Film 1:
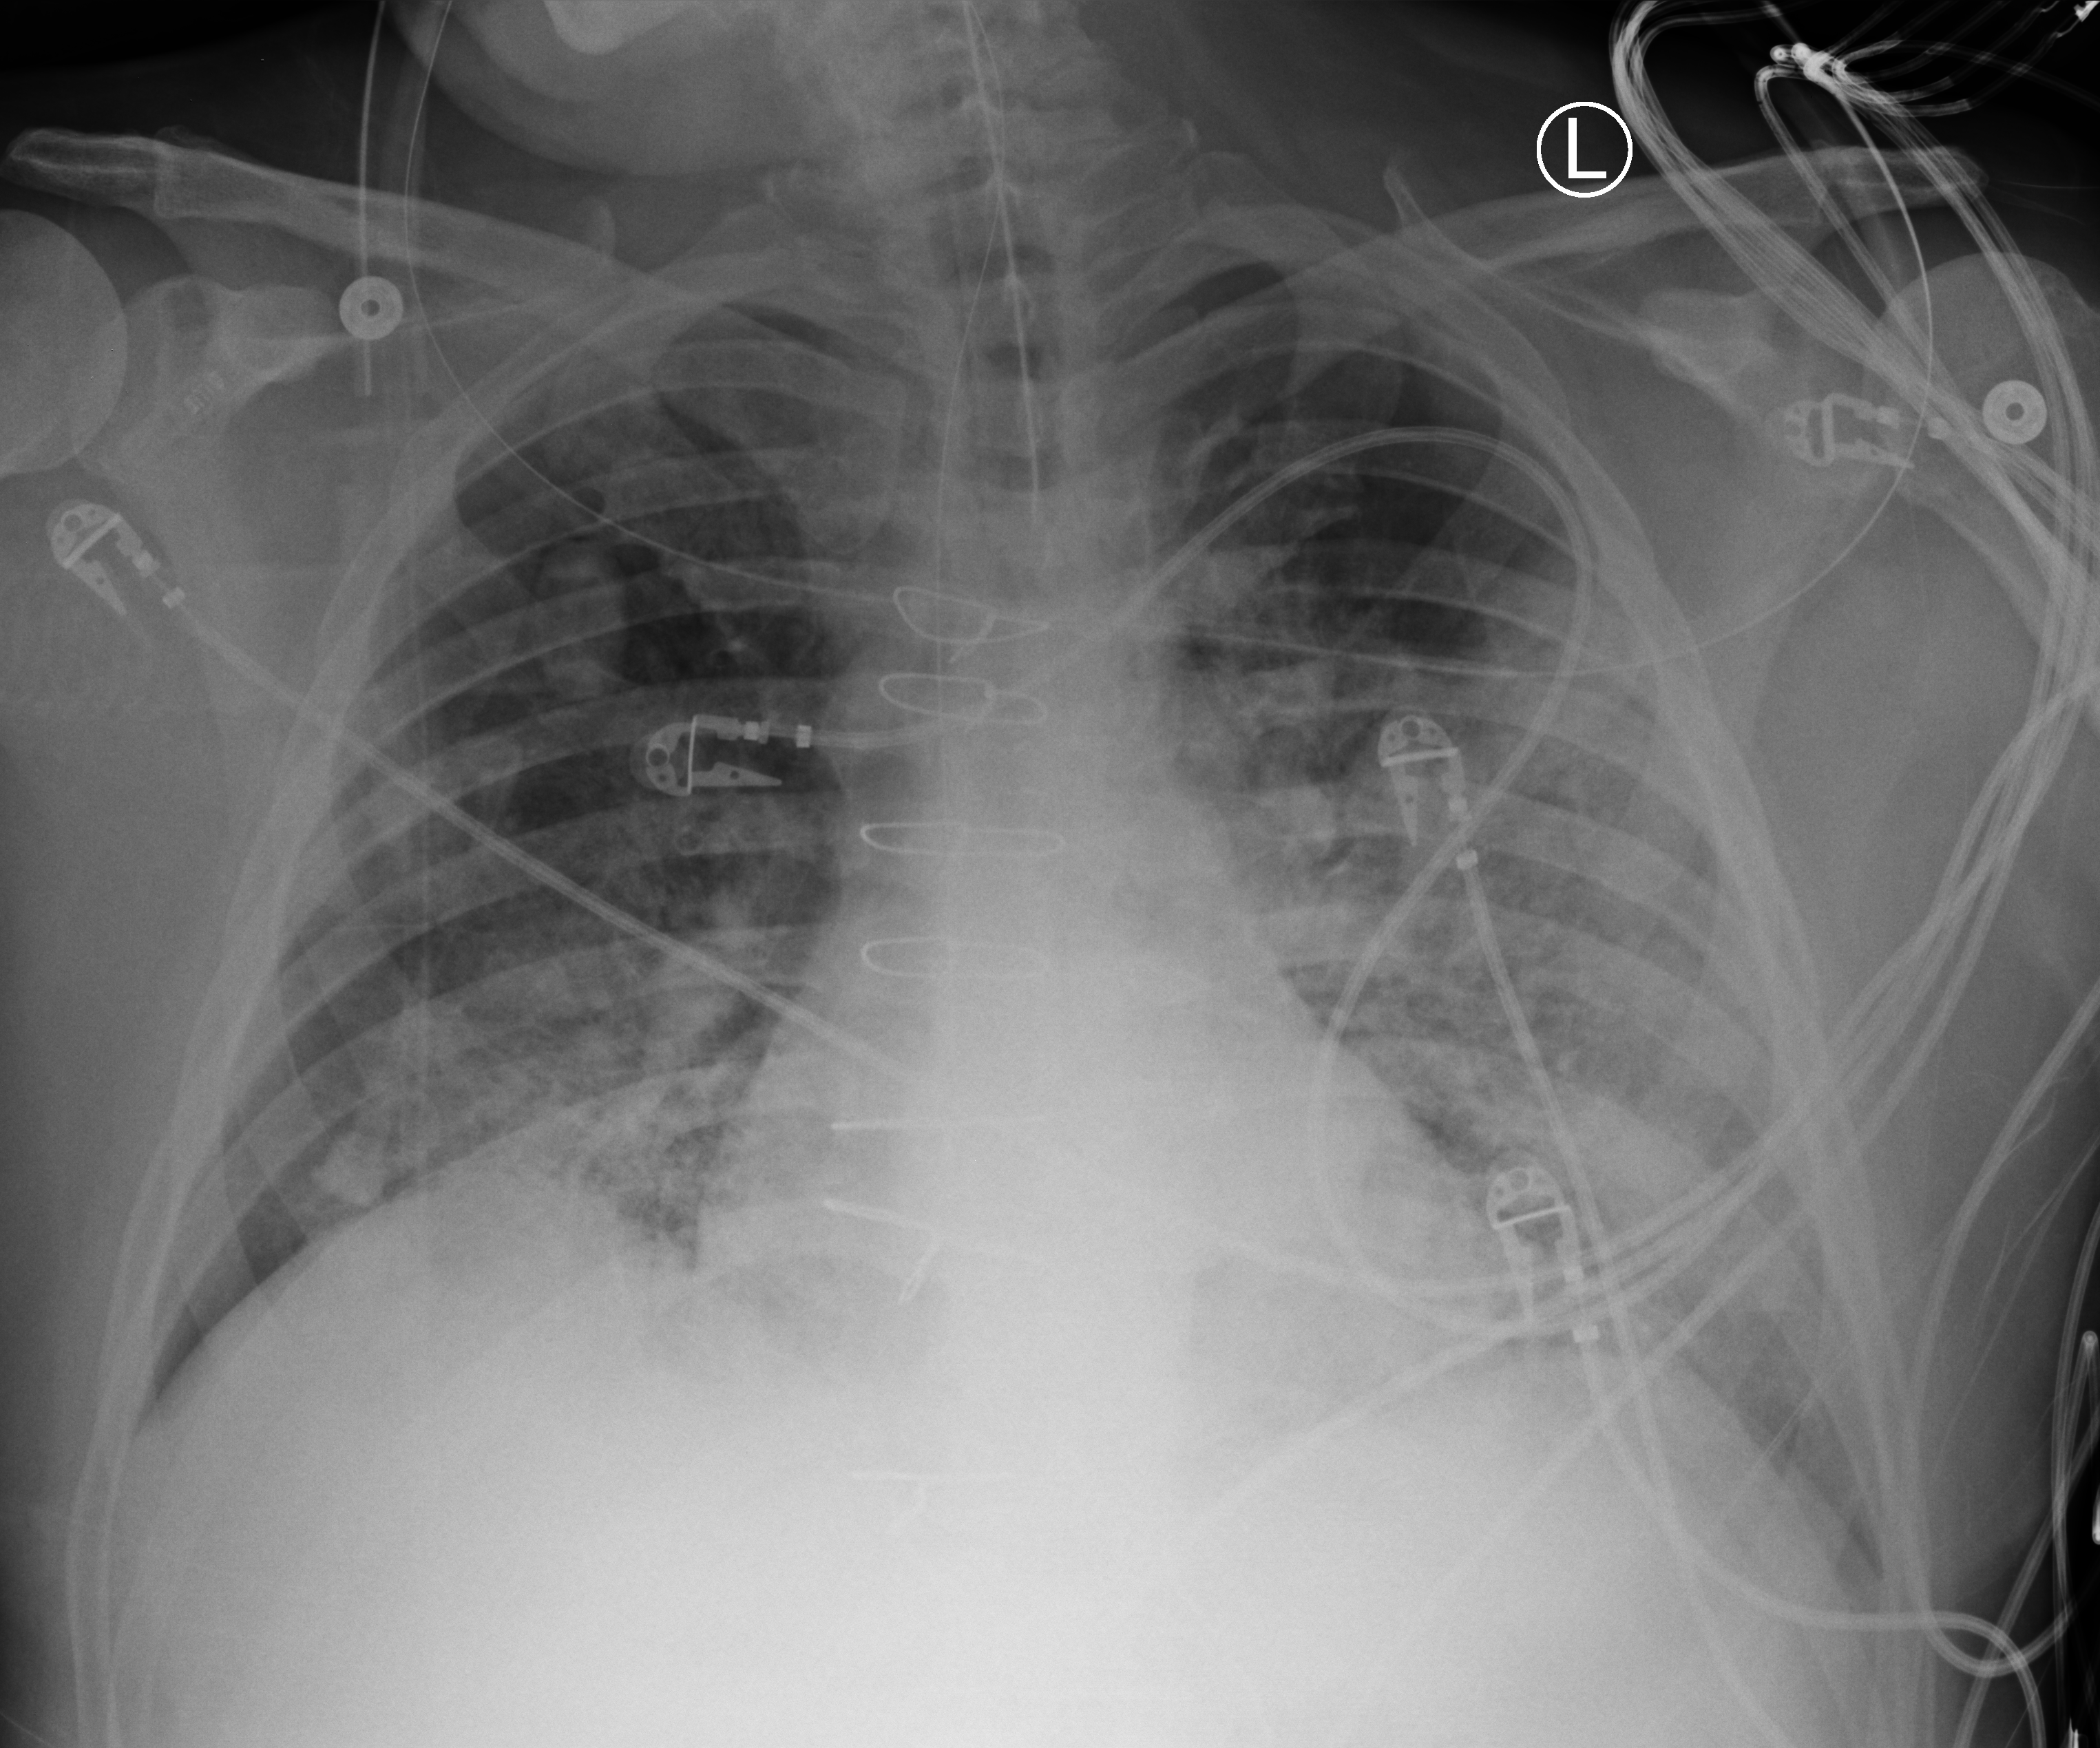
Frontal chest film.
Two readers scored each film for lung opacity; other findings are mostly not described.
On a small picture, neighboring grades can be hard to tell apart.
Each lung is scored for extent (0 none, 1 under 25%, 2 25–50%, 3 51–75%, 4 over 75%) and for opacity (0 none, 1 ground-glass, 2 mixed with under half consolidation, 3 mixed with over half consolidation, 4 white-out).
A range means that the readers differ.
Right lung extent 1–2, opacity 1–2; left lung extent 3, opacity 1–2. Mean totals: extent 4.5 of 8, opacity 3 of 8.
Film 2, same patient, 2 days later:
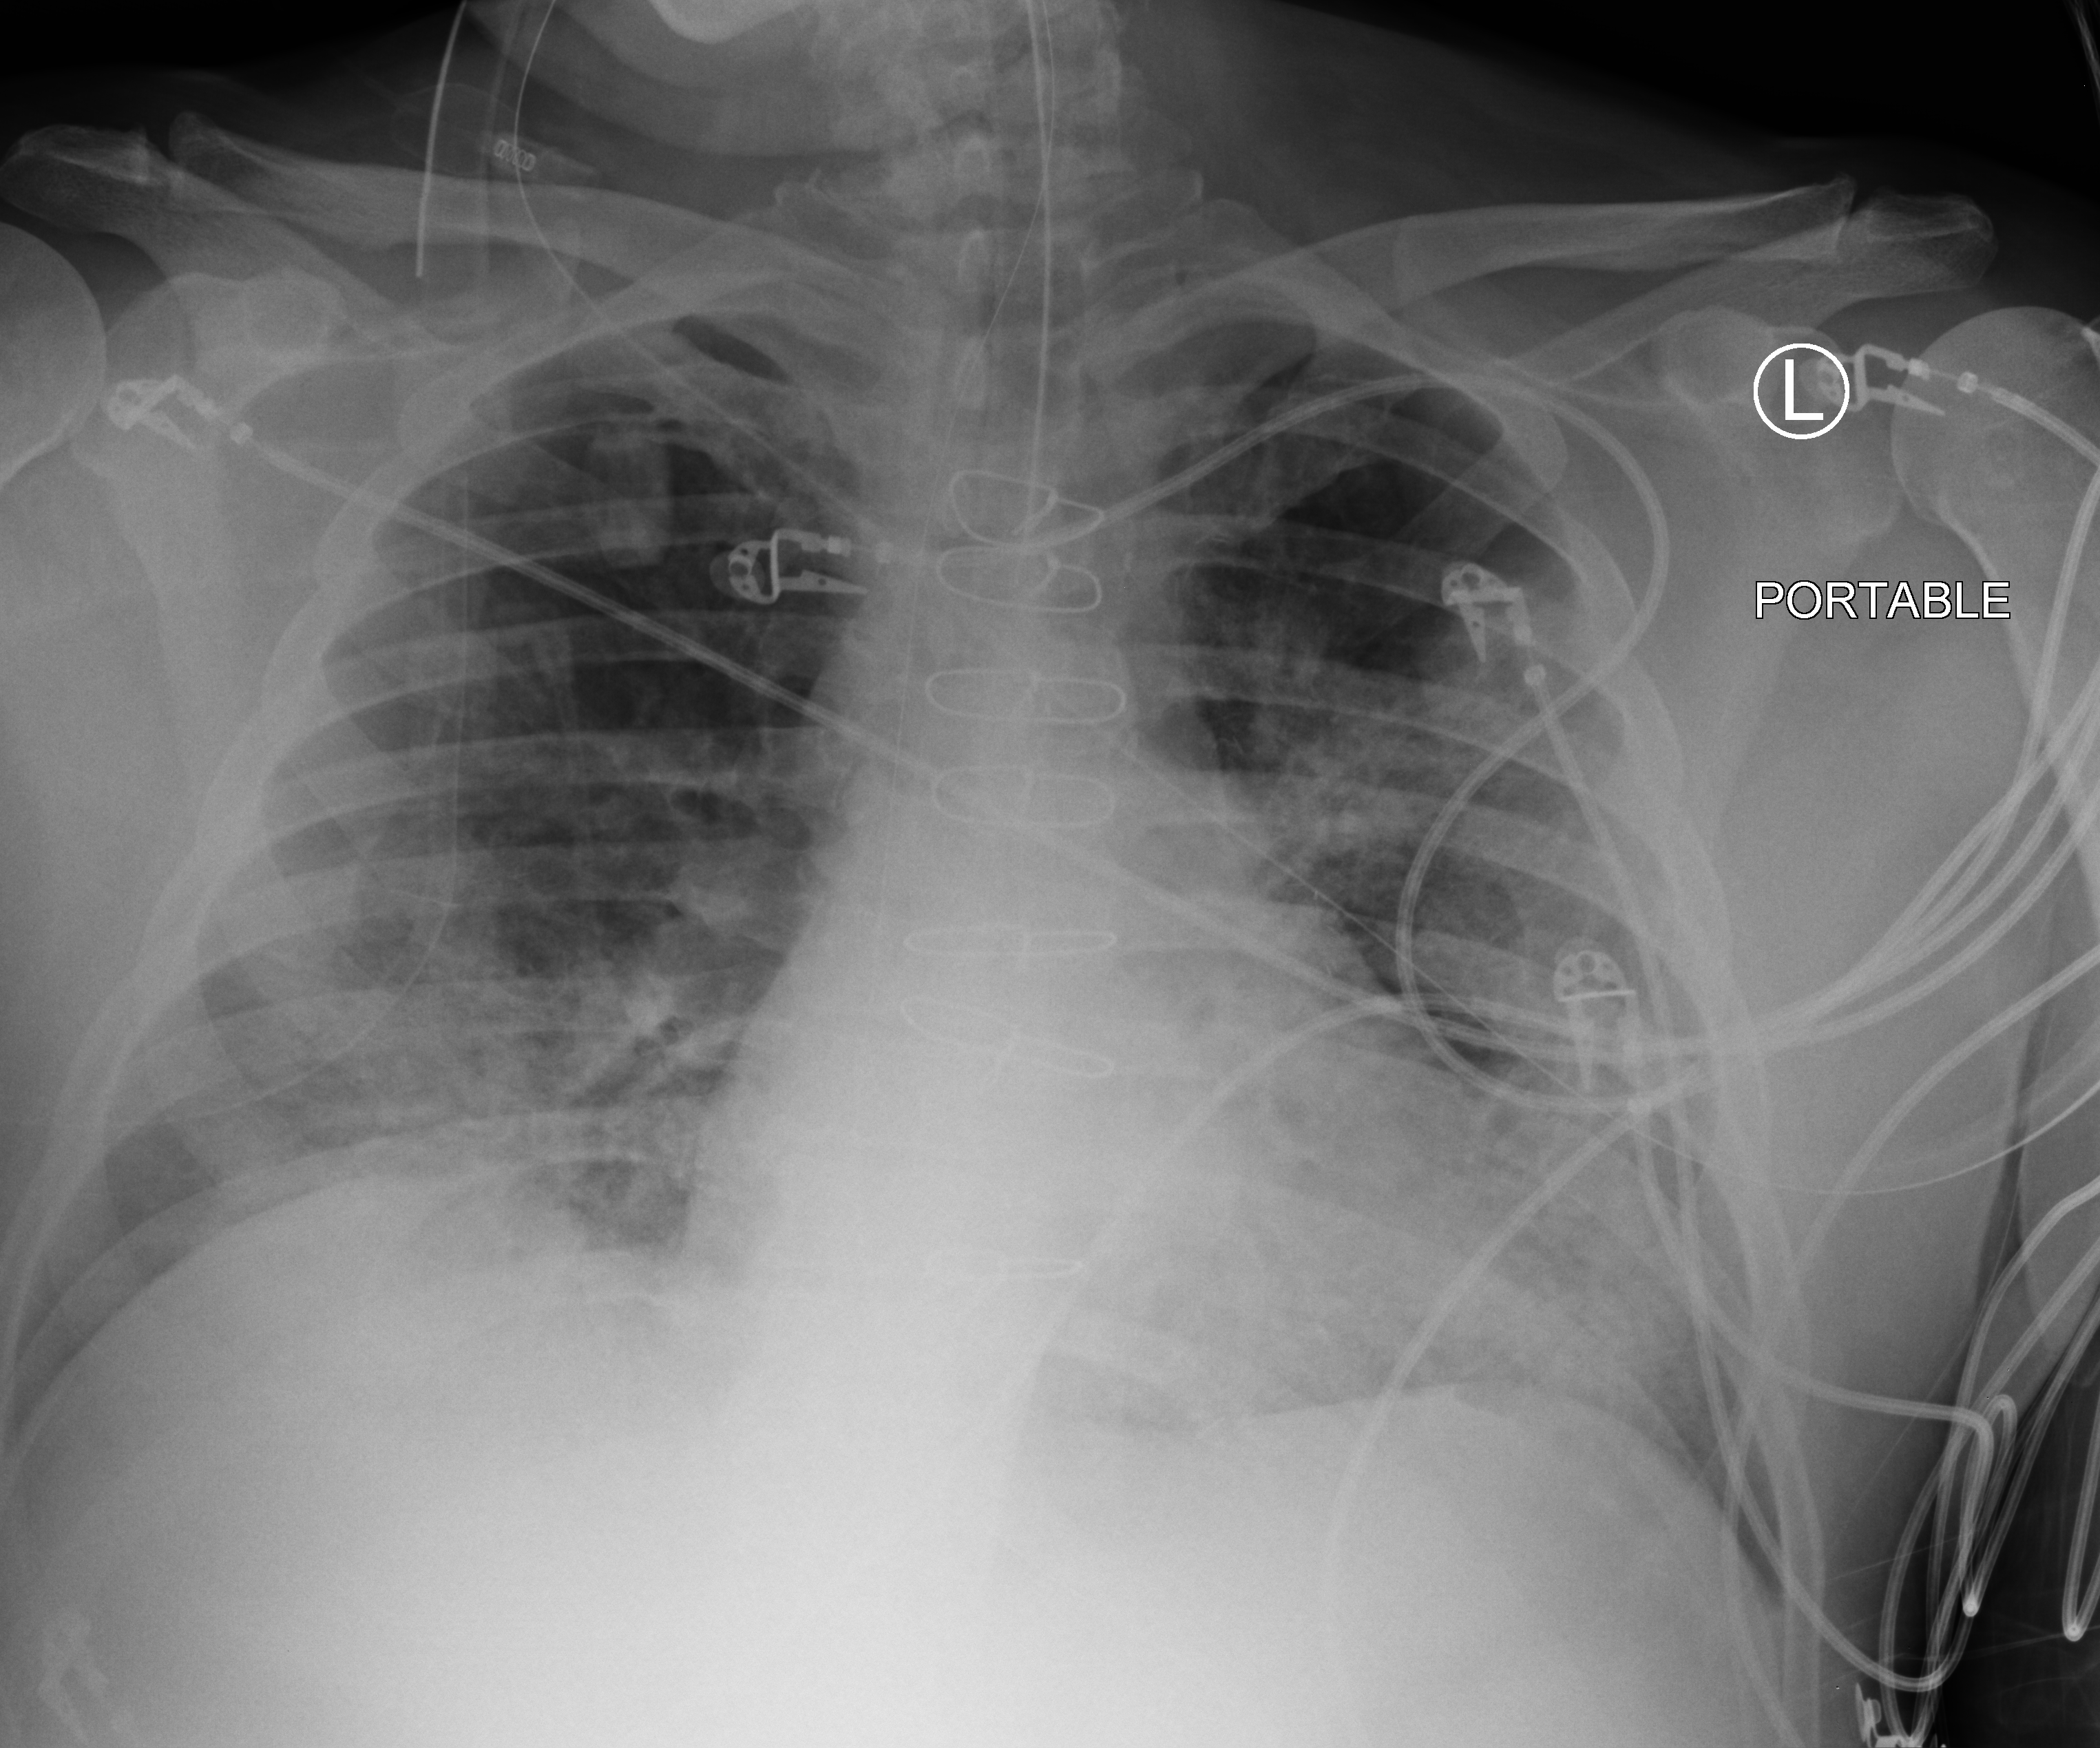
Right lung extent 2, opacity 1–2; left lung extent 3, opacity 1–2. Mean totals: extent 5 of 8, opacity 3 of 8.
Mean total extent rose from 4.5 of 8 on the first film to 5 on the last.